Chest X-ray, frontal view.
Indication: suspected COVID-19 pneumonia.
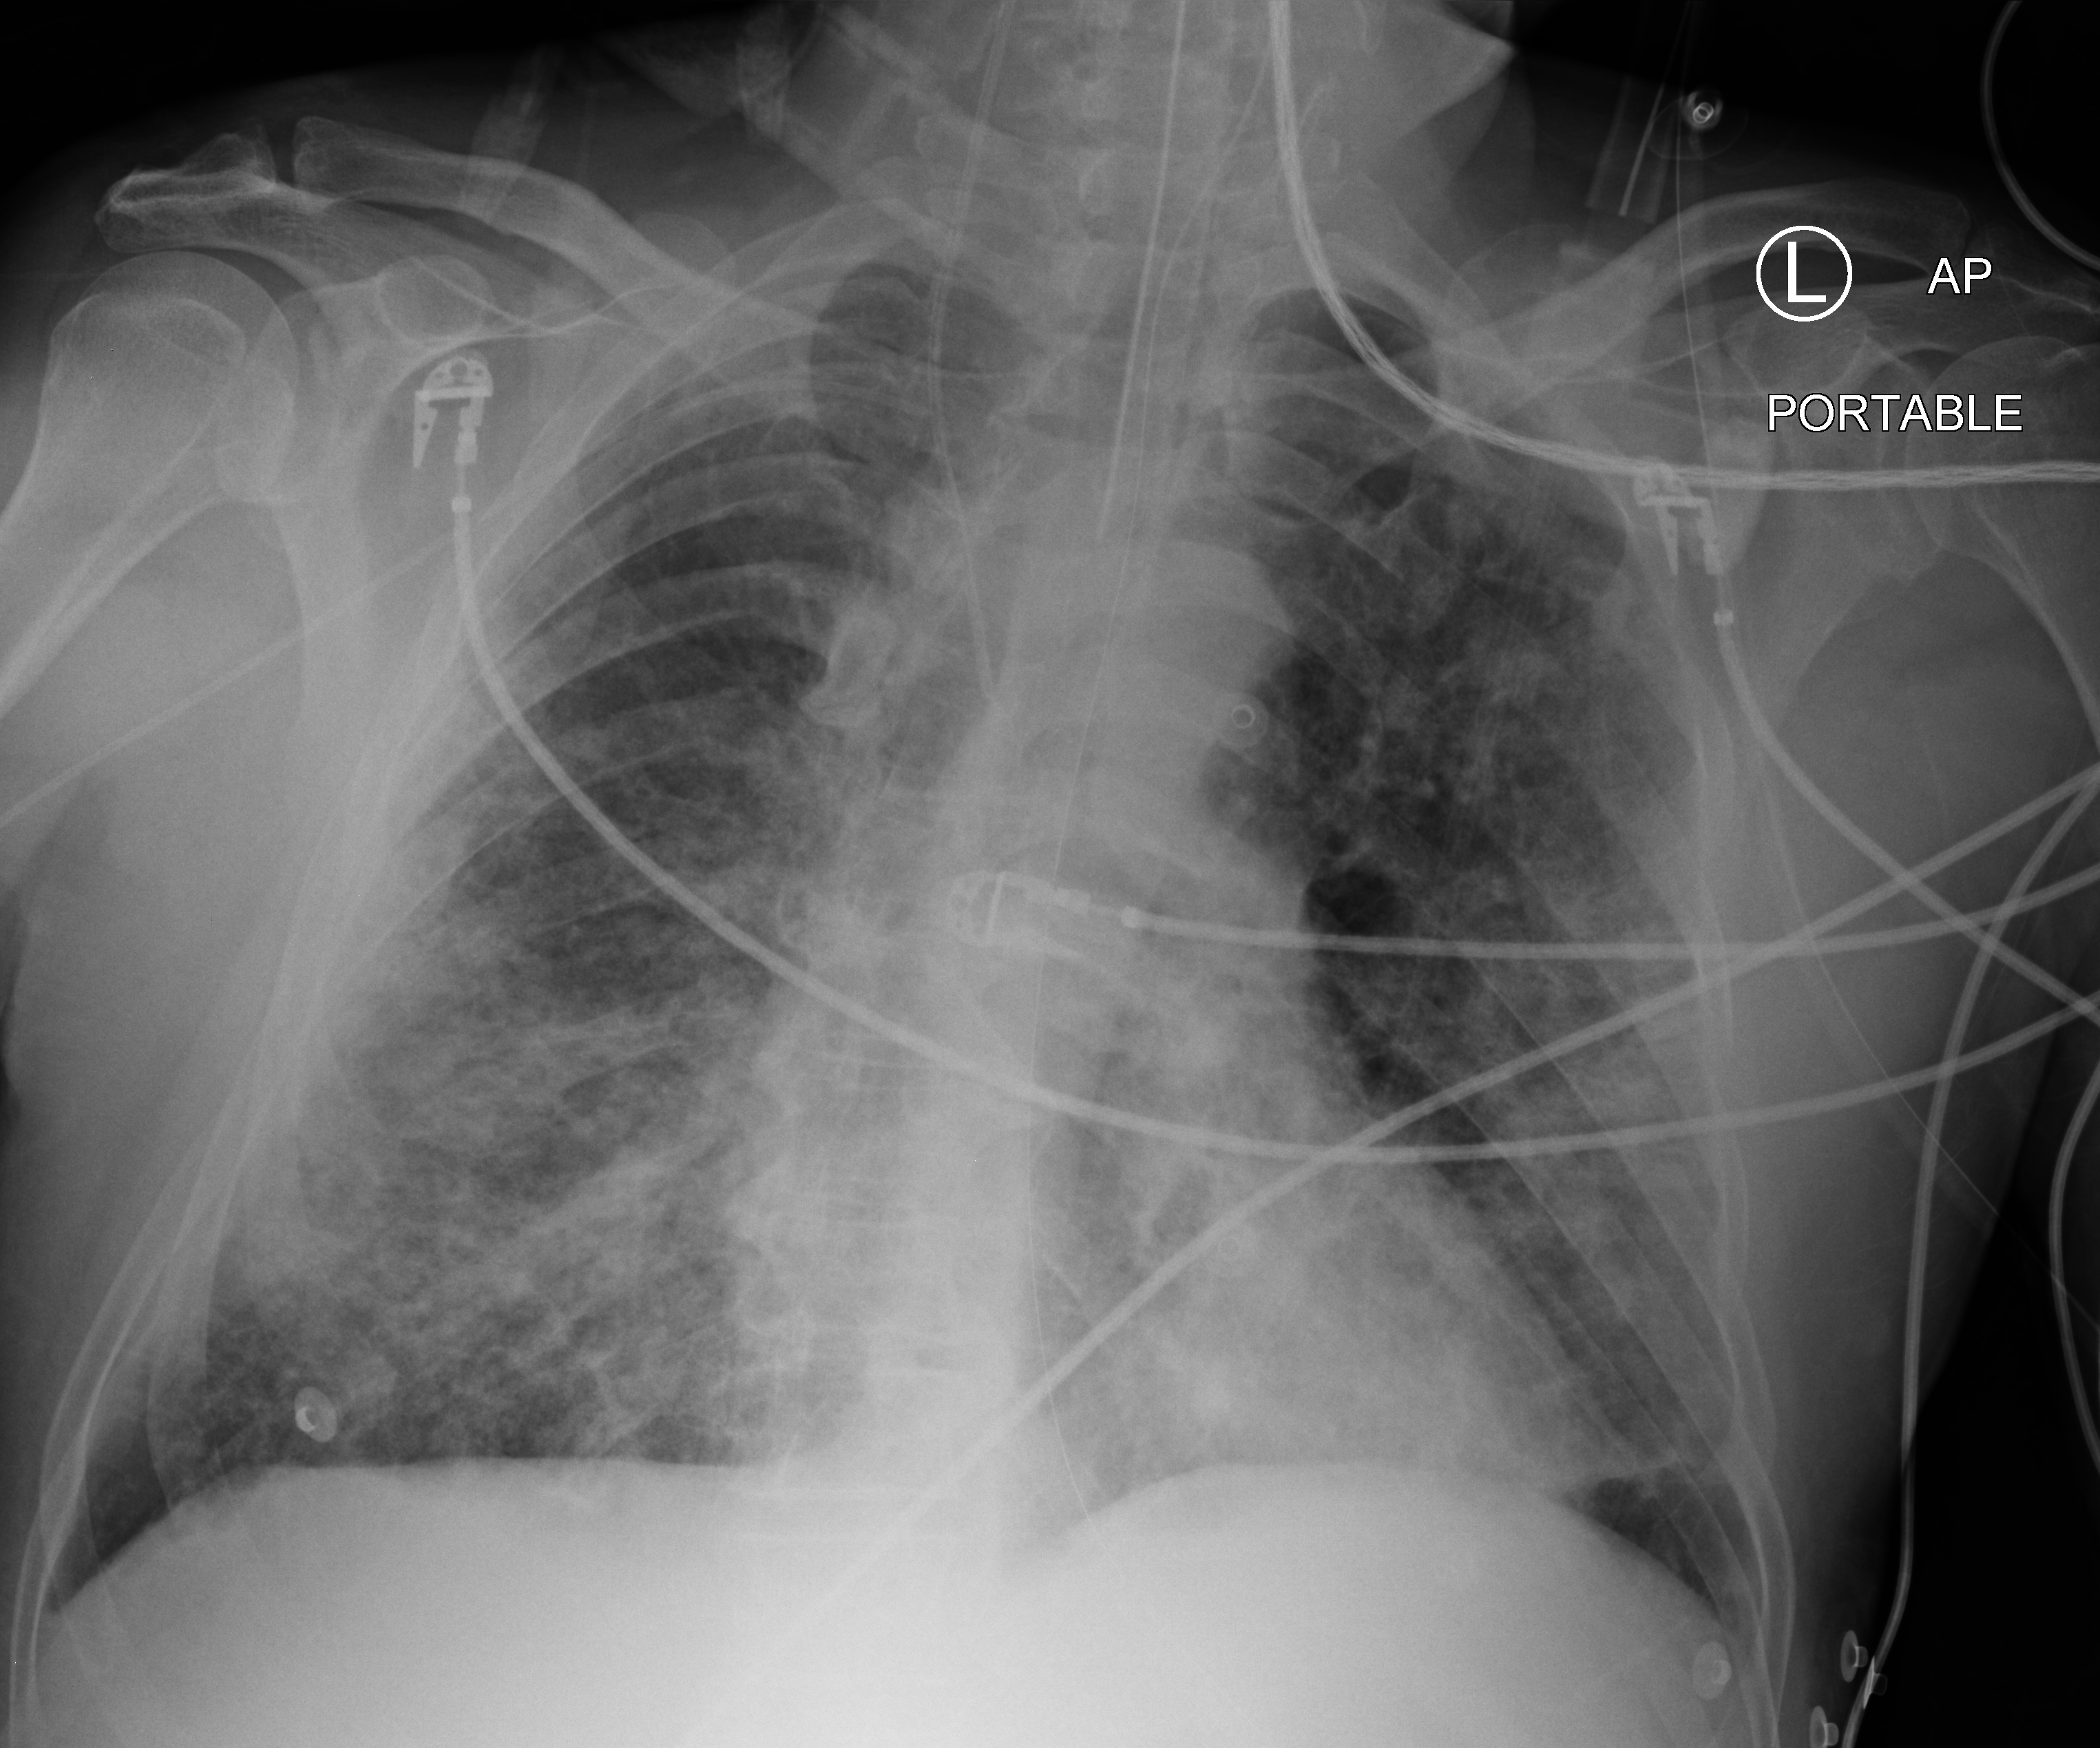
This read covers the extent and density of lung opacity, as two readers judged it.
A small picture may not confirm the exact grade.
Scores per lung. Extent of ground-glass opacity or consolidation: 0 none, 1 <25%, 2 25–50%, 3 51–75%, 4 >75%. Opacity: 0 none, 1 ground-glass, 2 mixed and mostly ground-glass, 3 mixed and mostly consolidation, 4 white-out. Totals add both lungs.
Reader 1: extent right 3, left 3 (total 6); opacity right 3, left 3 (total 6).
Reader 2: extent right 4, left 4 (total 8); opacity right 2, left 2 (total 4).